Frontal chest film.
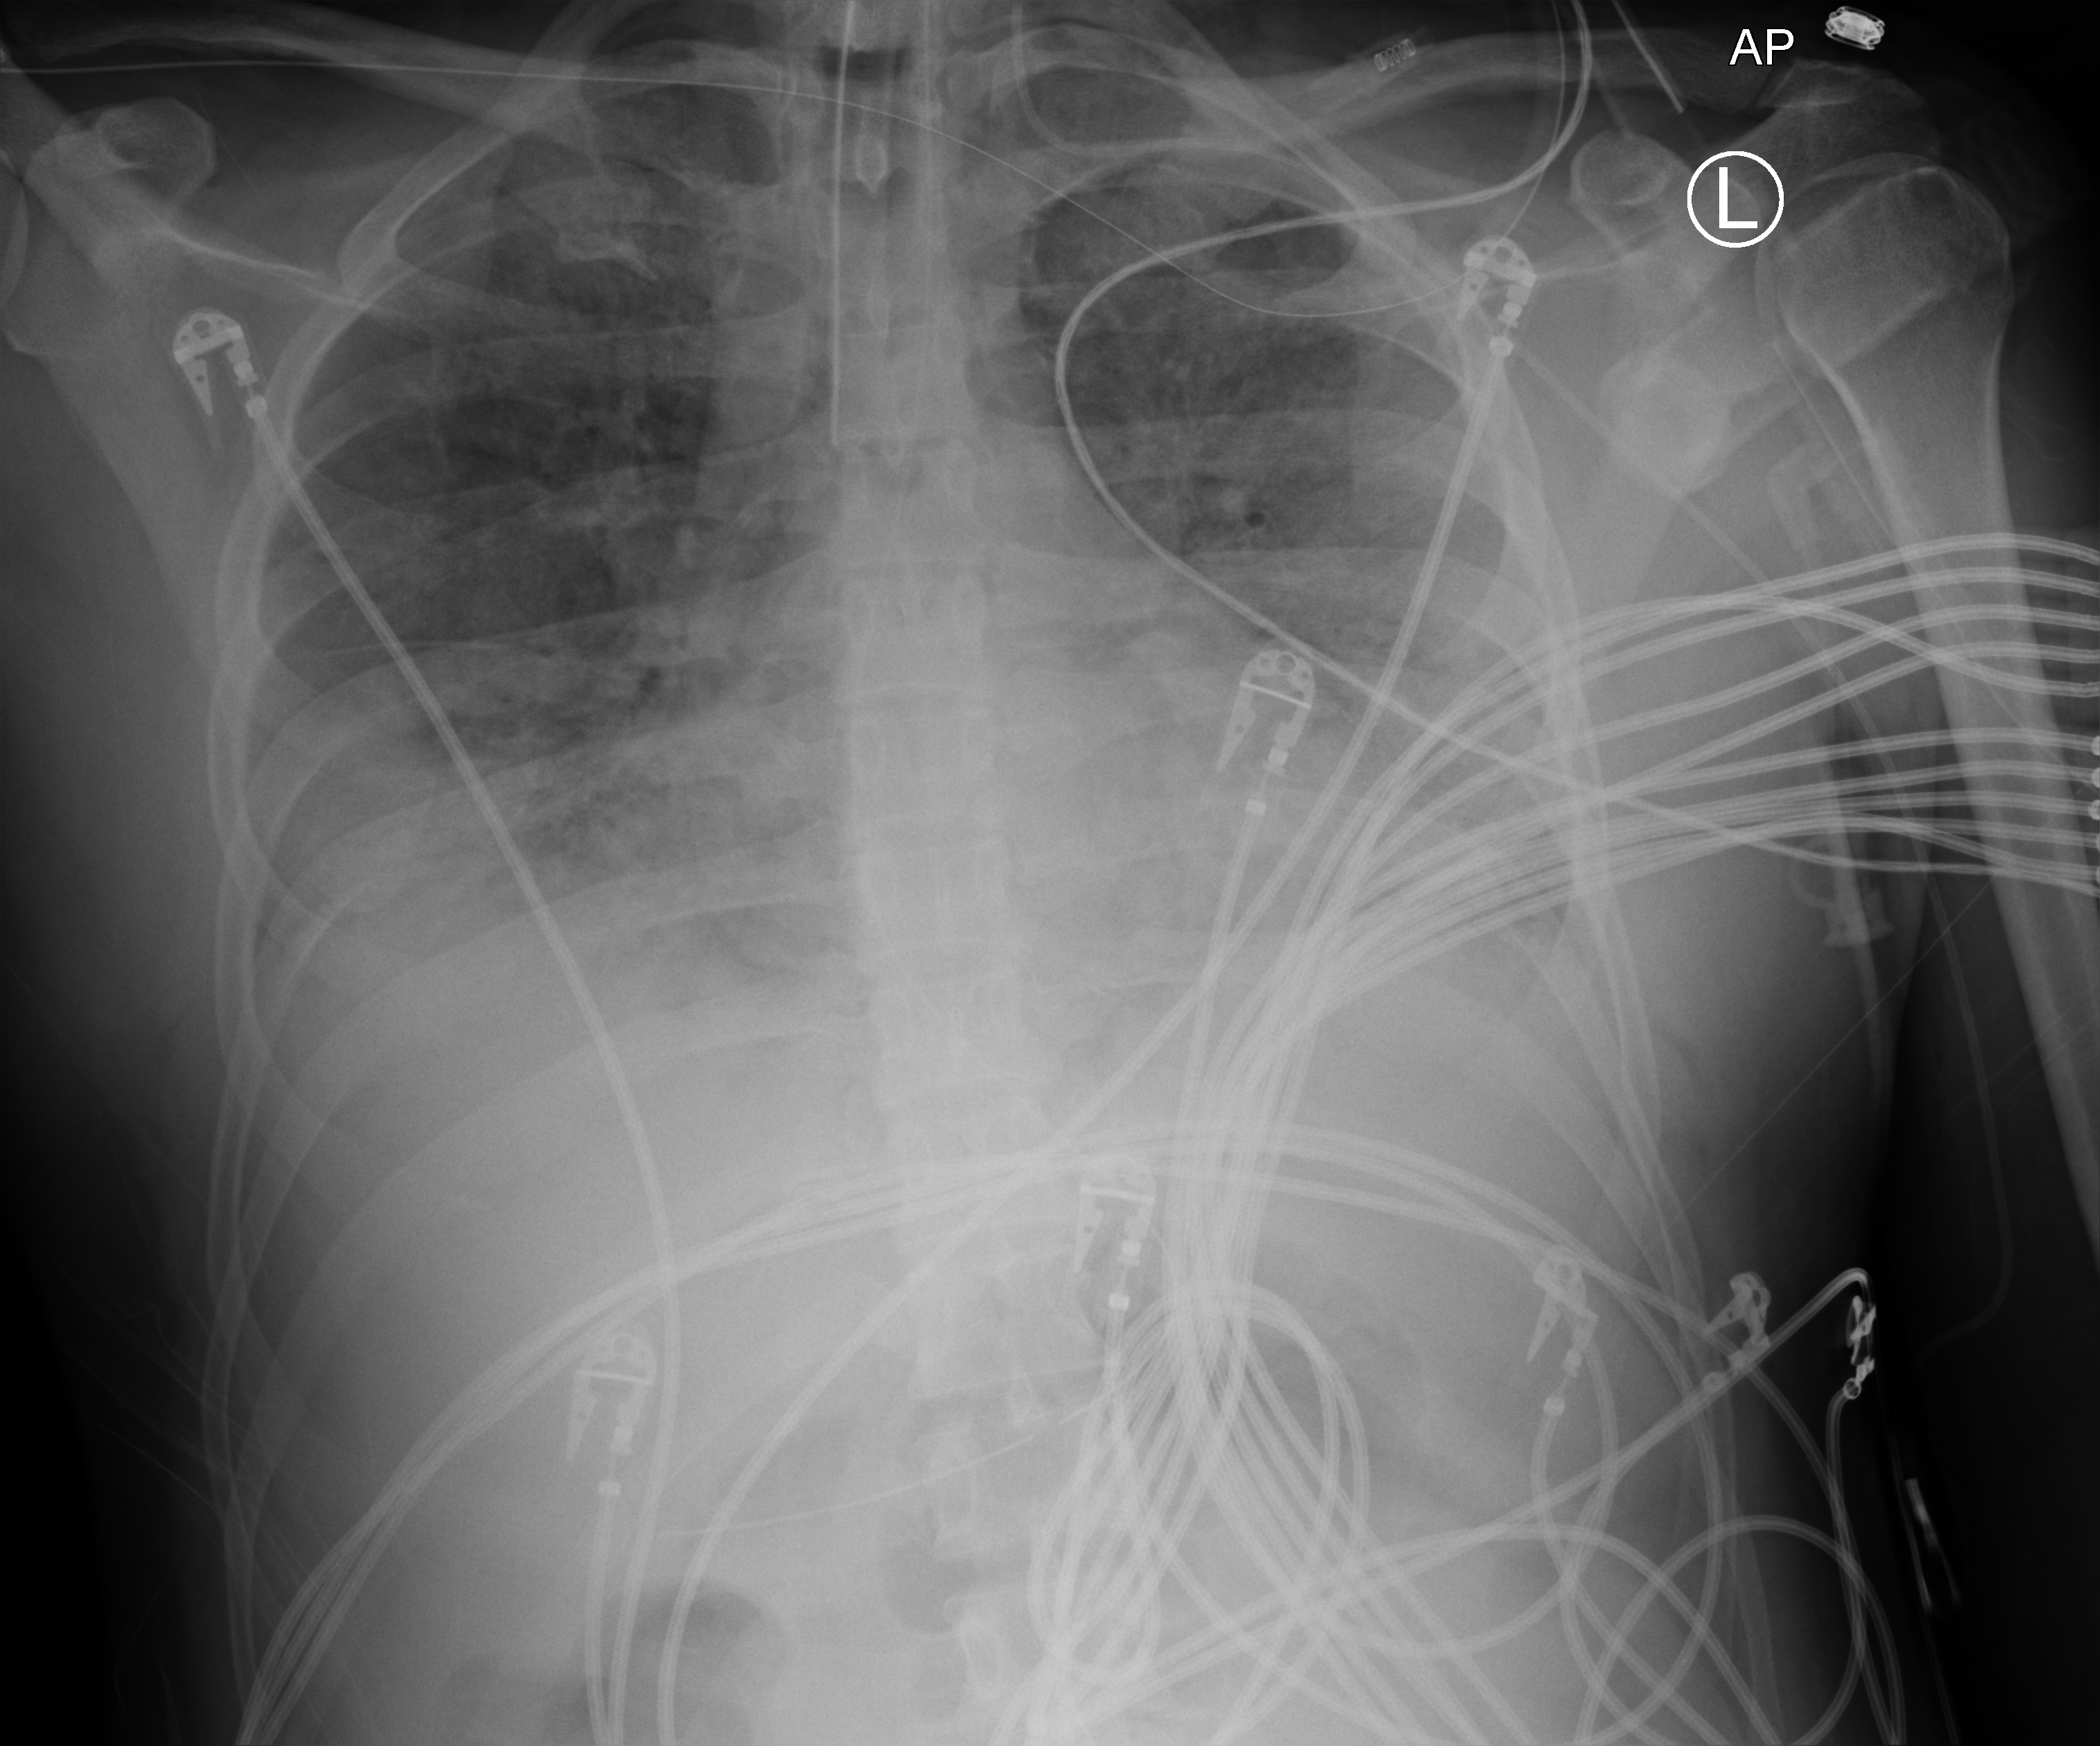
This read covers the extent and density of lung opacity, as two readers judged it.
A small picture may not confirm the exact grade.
Right lung: one reader saw mixed opacity, mostly consolidation, involving over 75%; the other saw mixed opacity, mostly ground-glass, involving over 75%. Left lung: one reader saw mixed opacity, mostly consolidation, involving over 75%; the other saw mixed opacity, mostly ground-glass, involving over 75%.